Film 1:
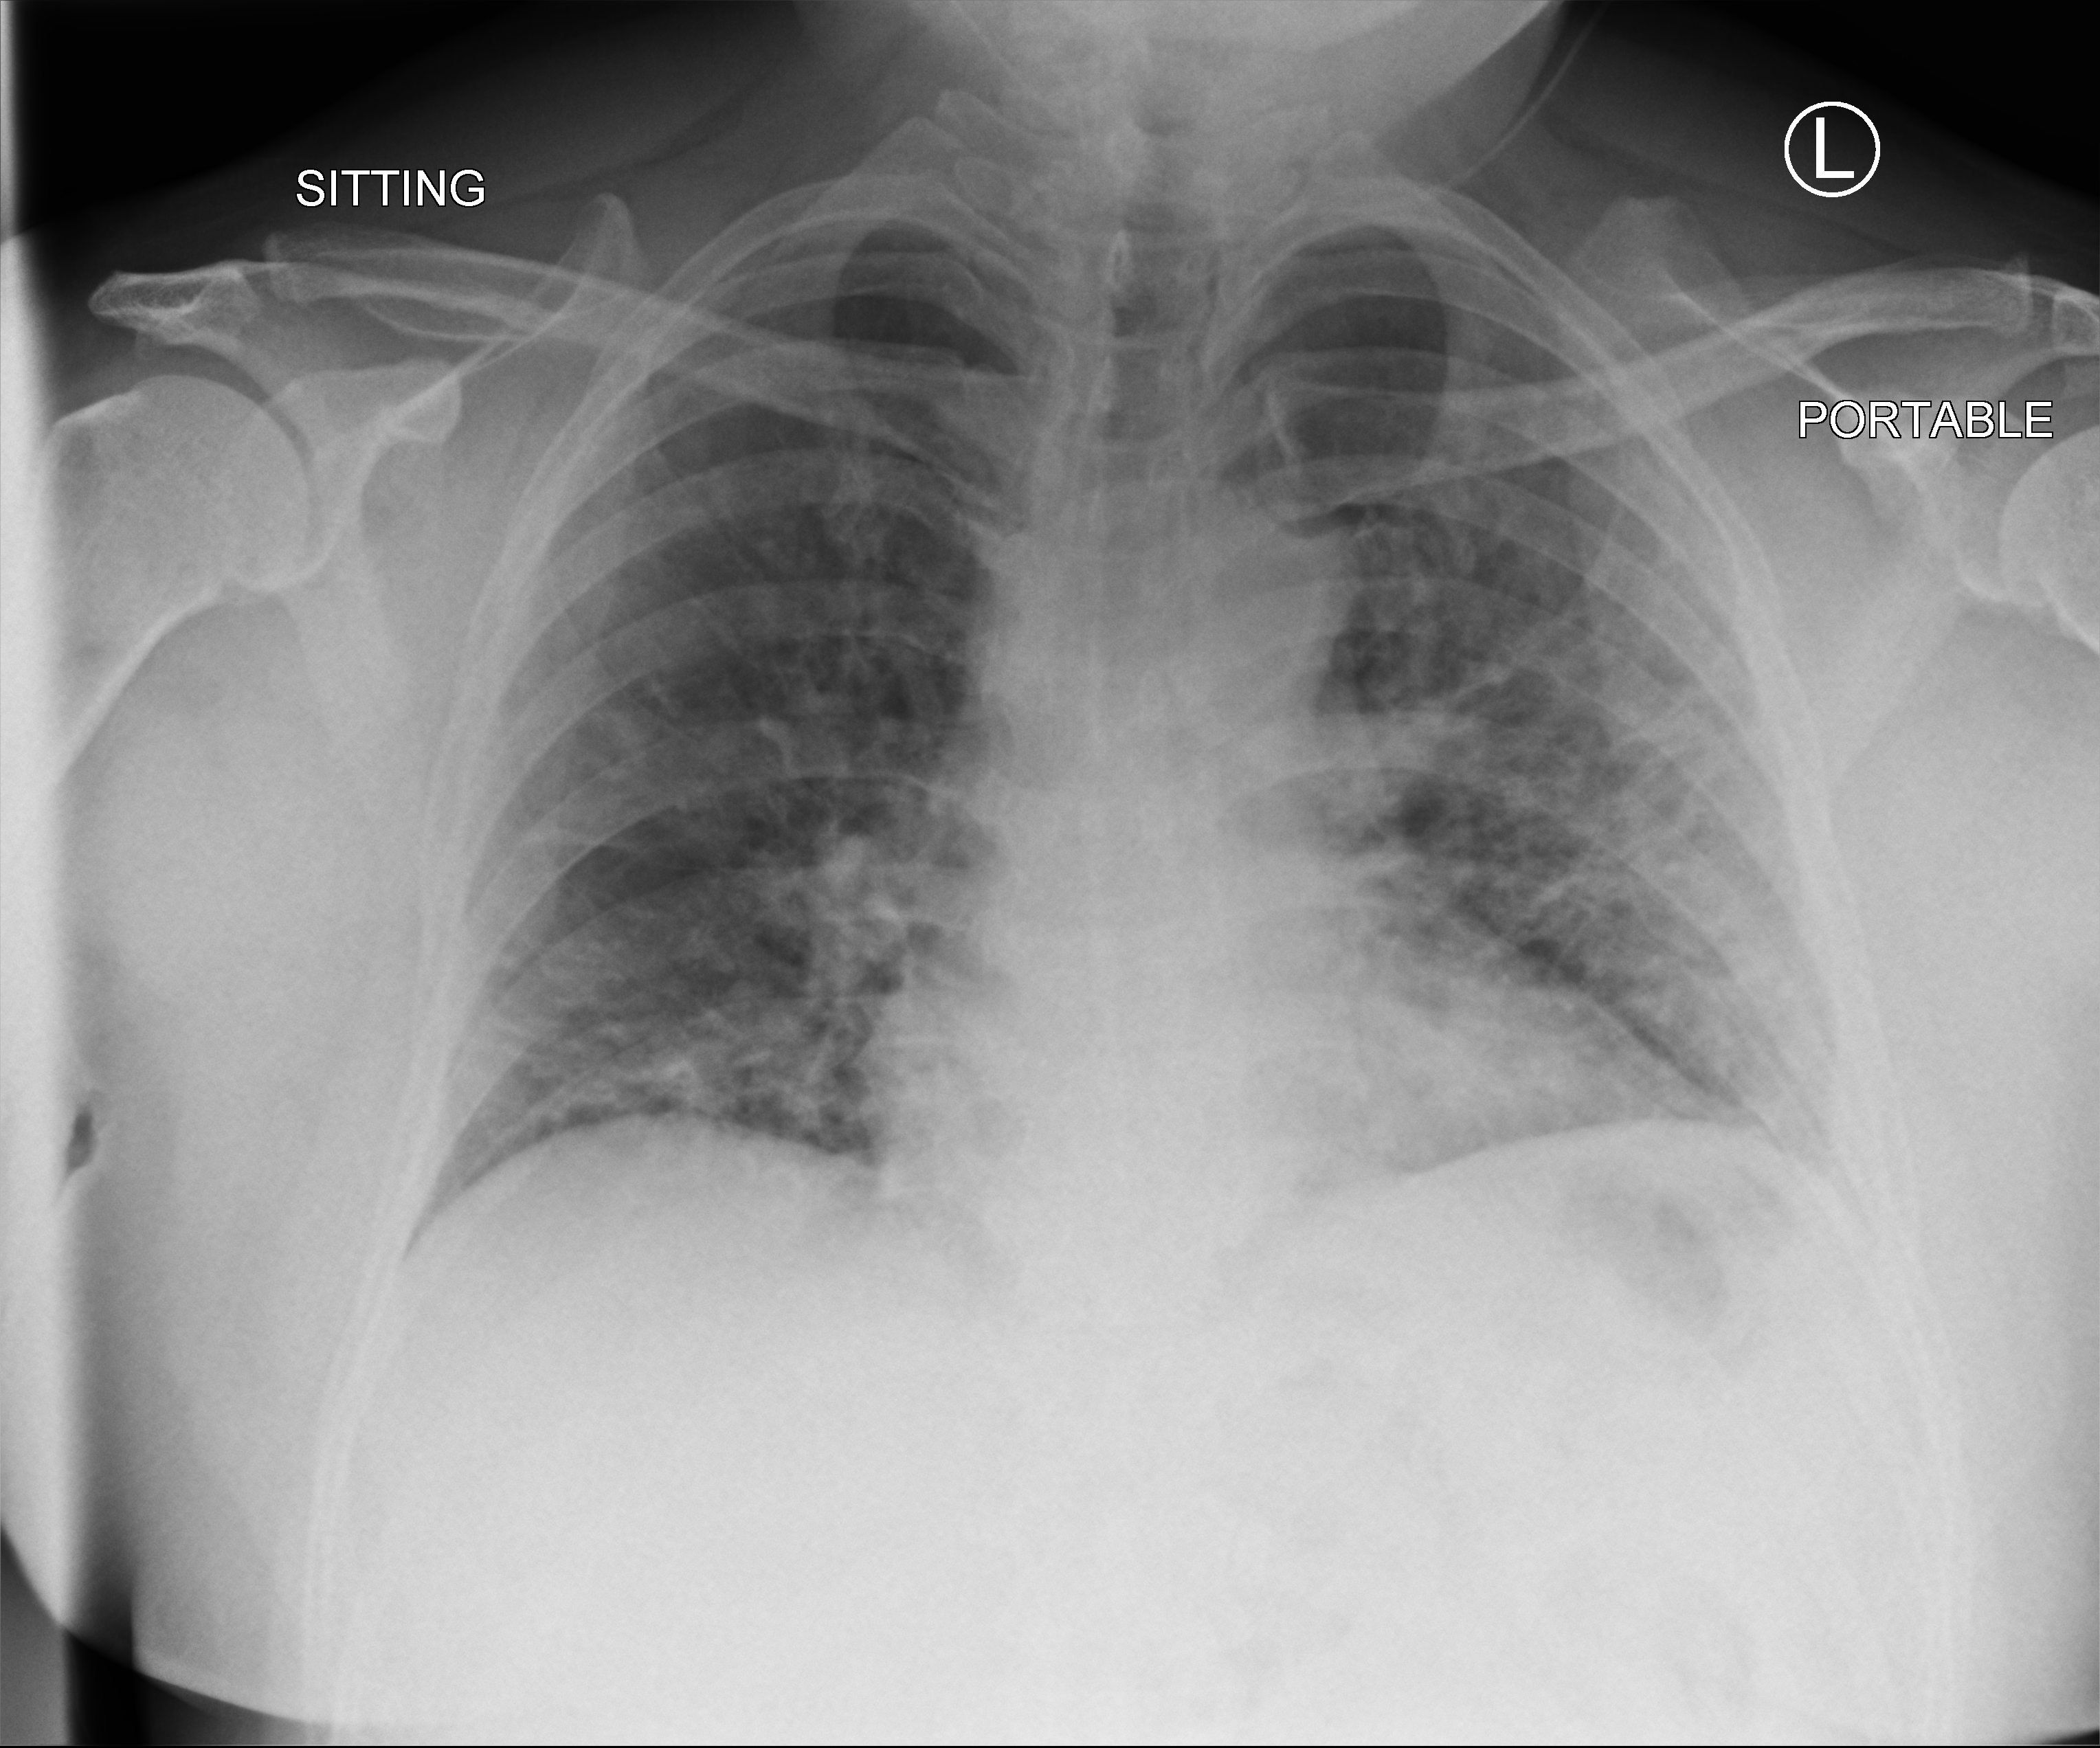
Chest X-ray, frontal view.
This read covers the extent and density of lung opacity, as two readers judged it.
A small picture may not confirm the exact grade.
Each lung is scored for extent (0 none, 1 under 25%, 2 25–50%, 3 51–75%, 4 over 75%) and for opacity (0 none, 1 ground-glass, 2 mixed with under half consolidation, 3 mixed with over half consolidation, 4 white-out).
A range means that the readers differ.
Right lung extent 1, opacity 1–2; left lung extent 1–3, opacity 1–2. Mean totals: extent 3 of 8, opacity 3 of 8.
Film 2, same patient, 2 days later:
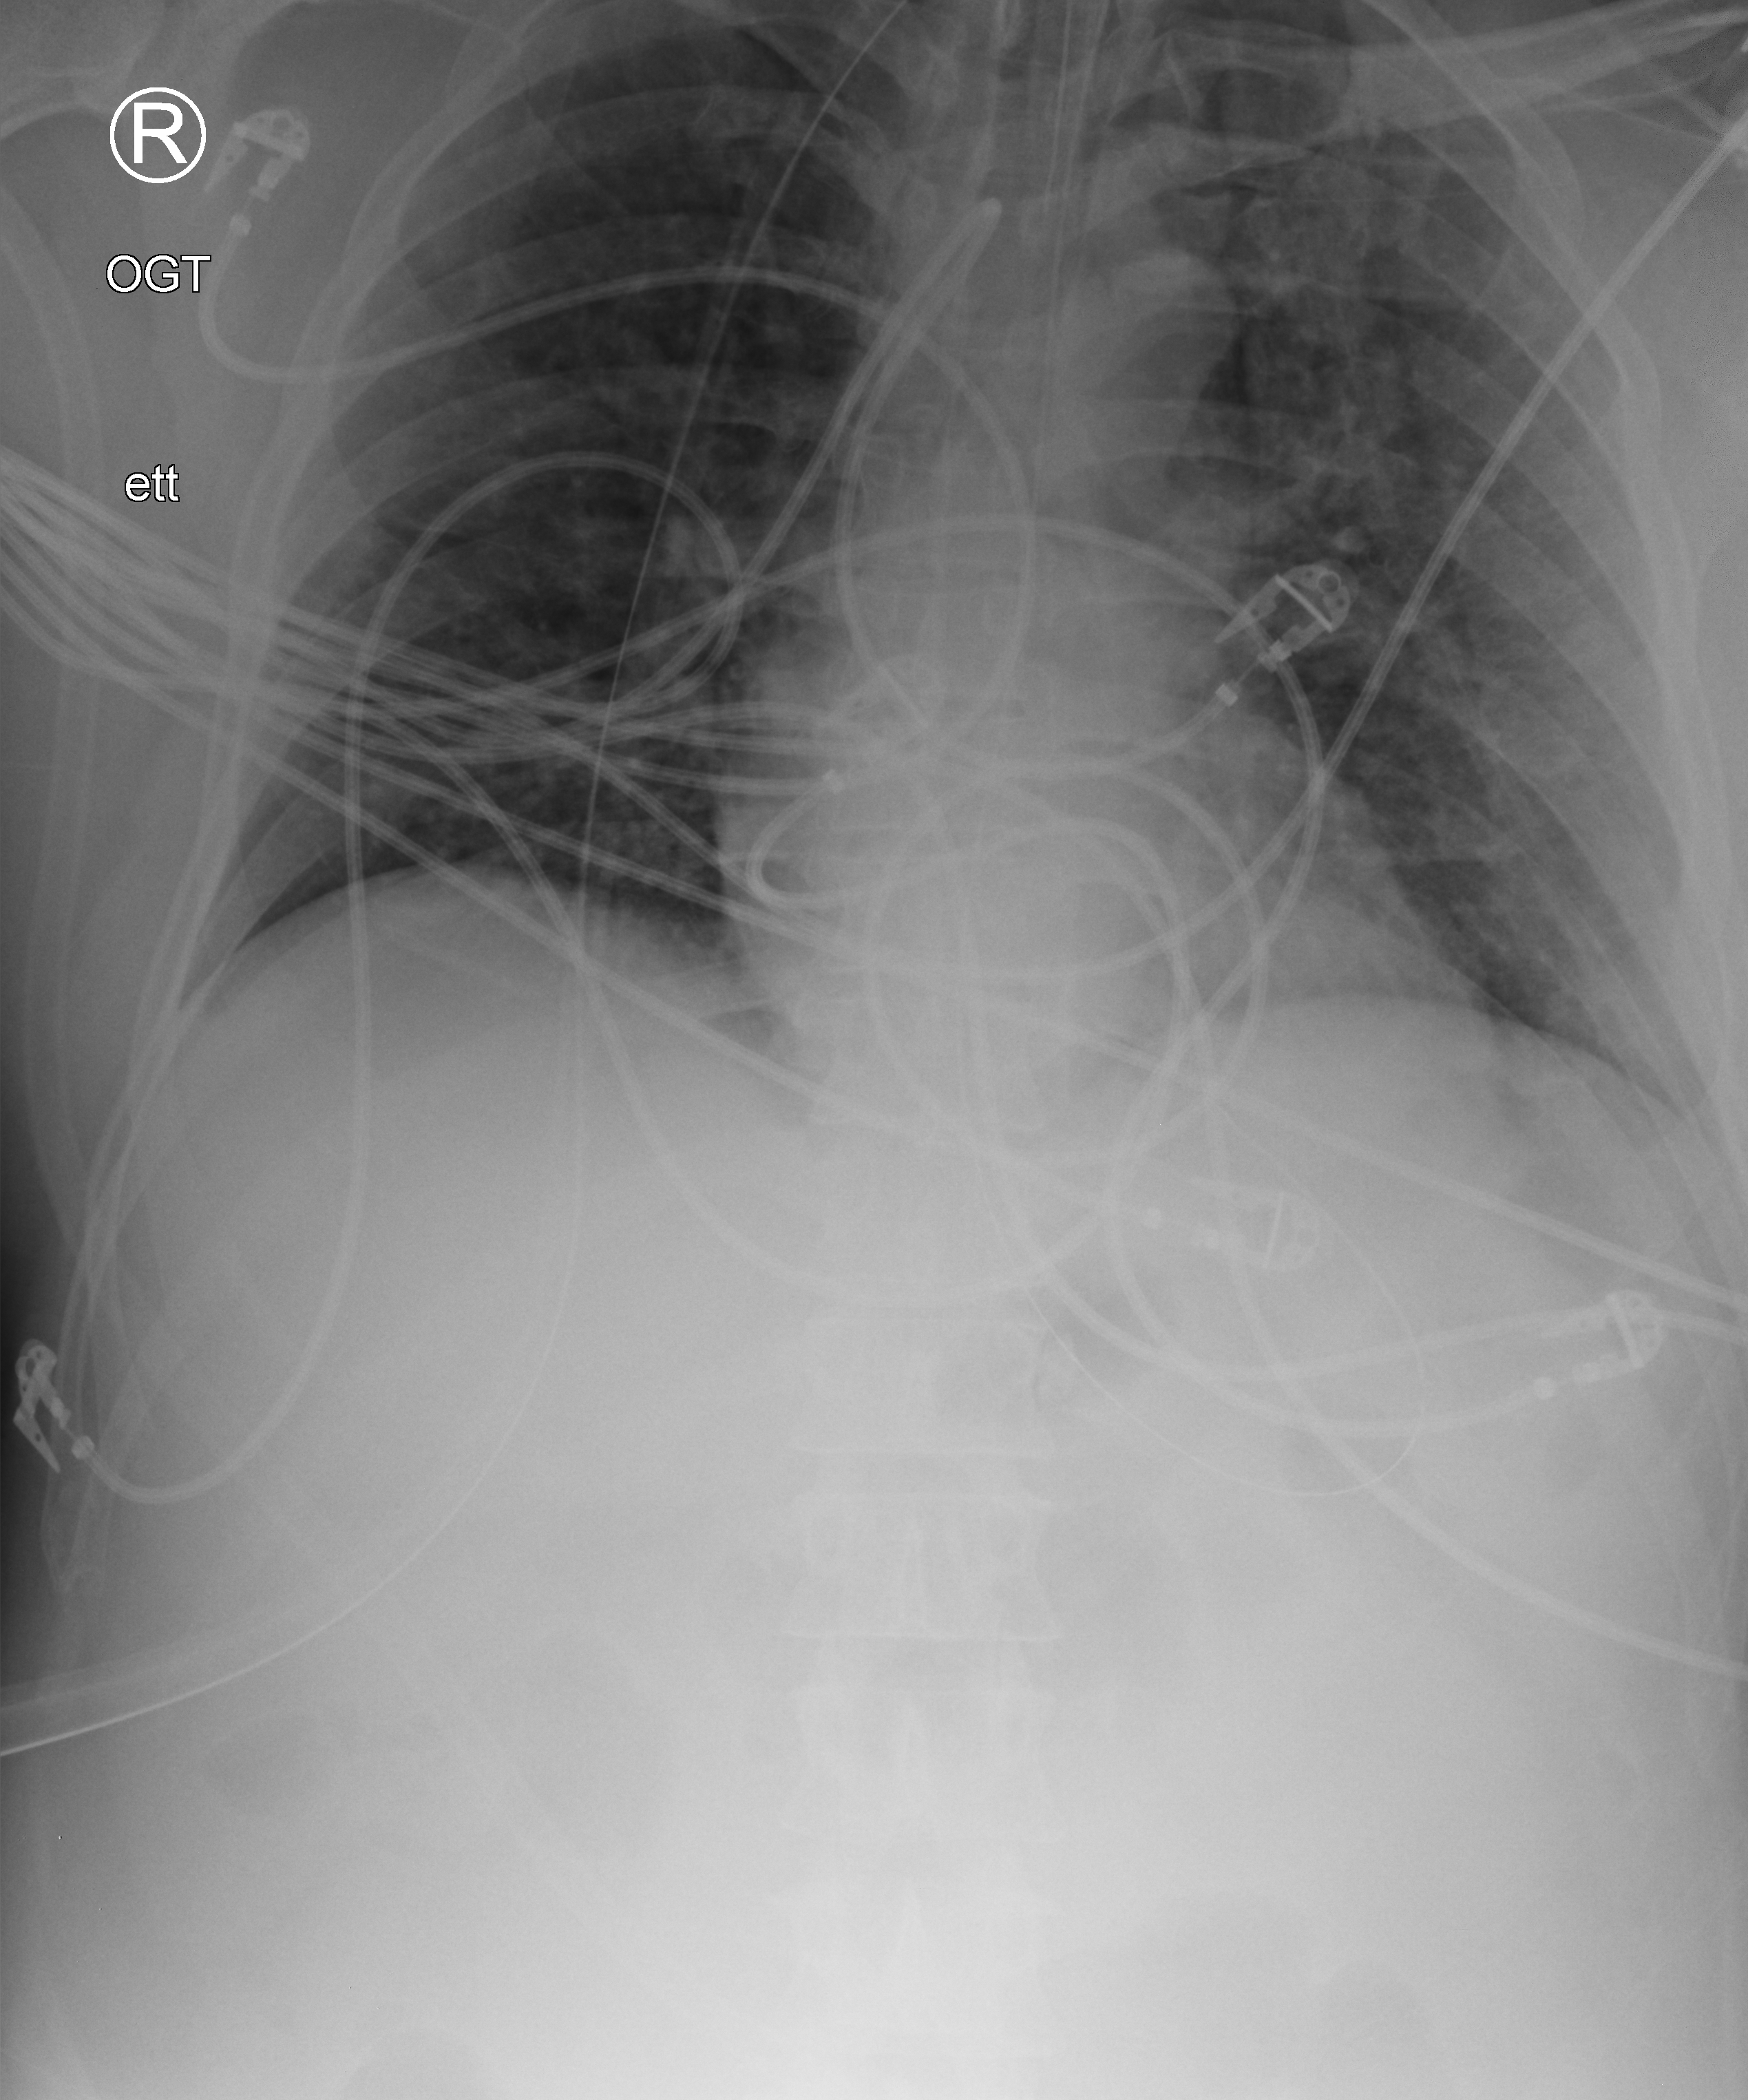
Right lung extent 0, opacity 0; left lung extent 2, opacity 2. Mean totals: extent 2 of 8, opacity 2 of 8.
From the first film to the last, mean total extent fell from 3 to 2 of 8.